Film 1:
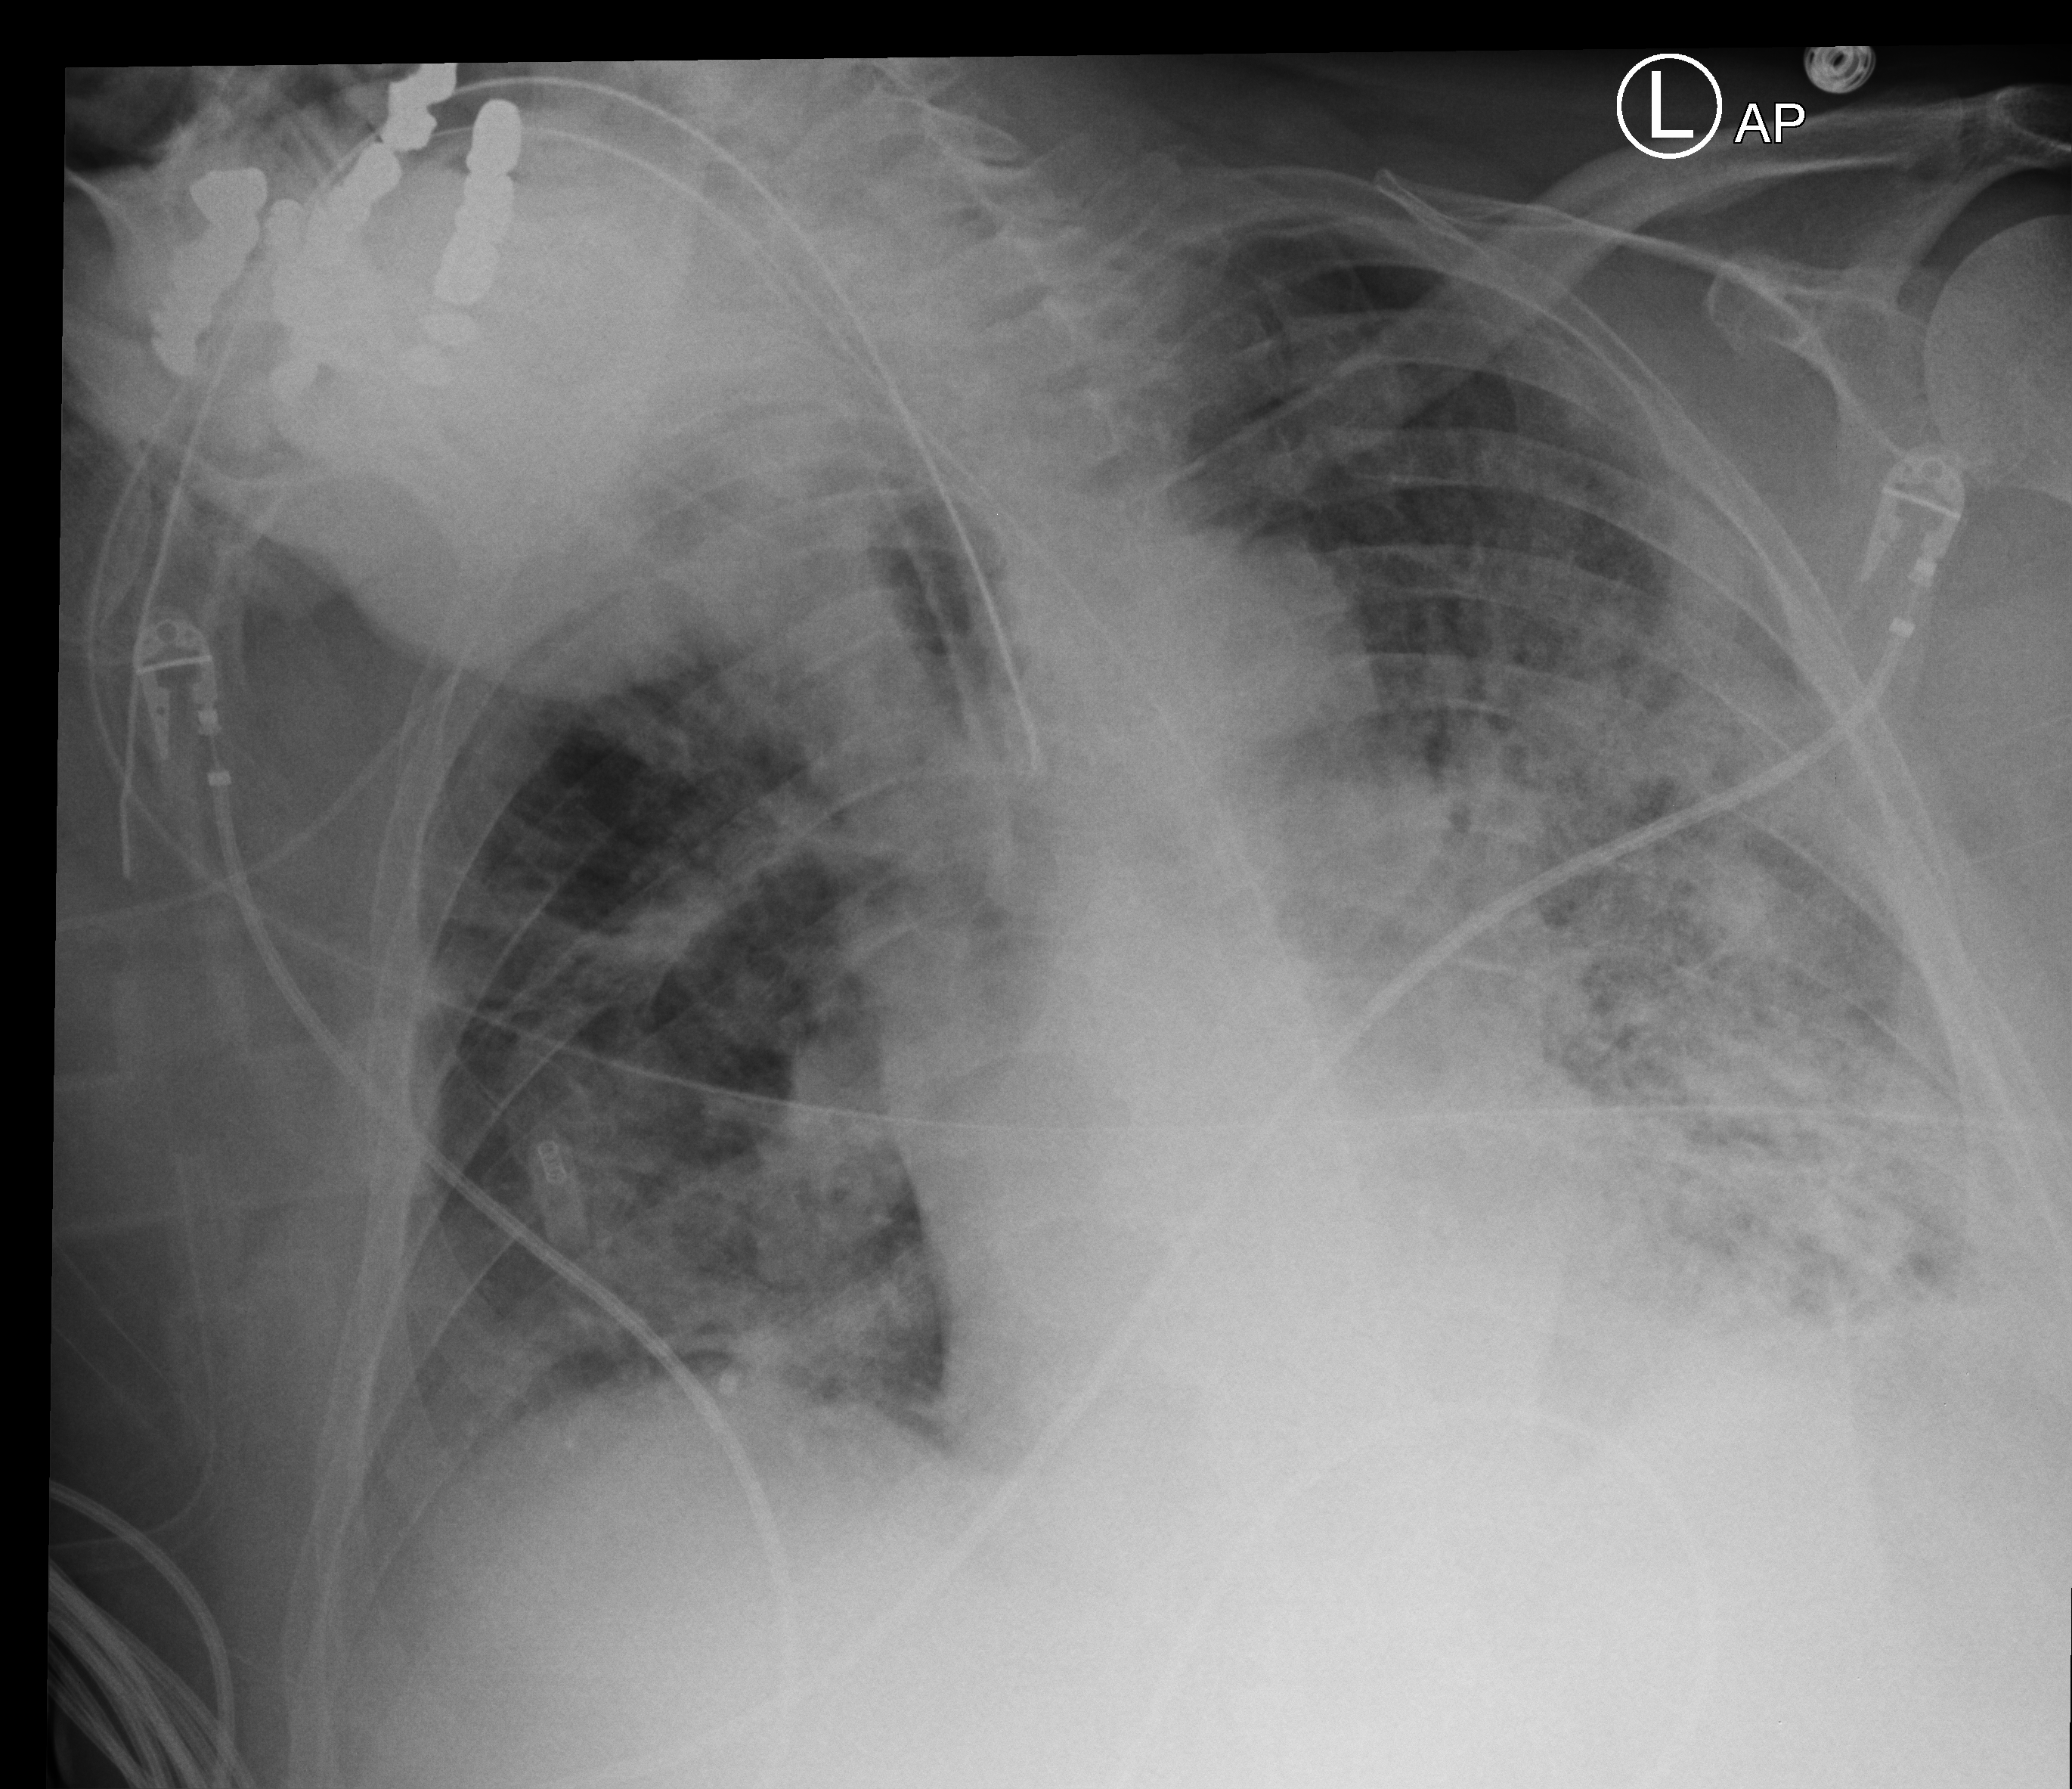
Chest X-ray, frontal view.
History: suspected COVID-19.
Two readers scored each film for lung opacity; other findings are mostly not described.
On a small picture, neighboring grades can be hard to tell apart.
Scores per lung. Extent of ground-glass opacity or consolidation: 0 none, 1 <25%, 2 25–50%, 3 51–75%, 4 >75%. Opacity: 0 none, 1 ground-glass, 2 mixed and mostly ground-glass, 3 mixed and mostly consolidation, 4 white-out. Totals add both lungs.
{"reads": [{"right_extent": 4, "right_opacity": 3, "left_extent": 4, "left_opacity": 3}, {"right_extent": 4, "right_opacity": 3, "left_extent": 4, "left_opacity": 3}]}
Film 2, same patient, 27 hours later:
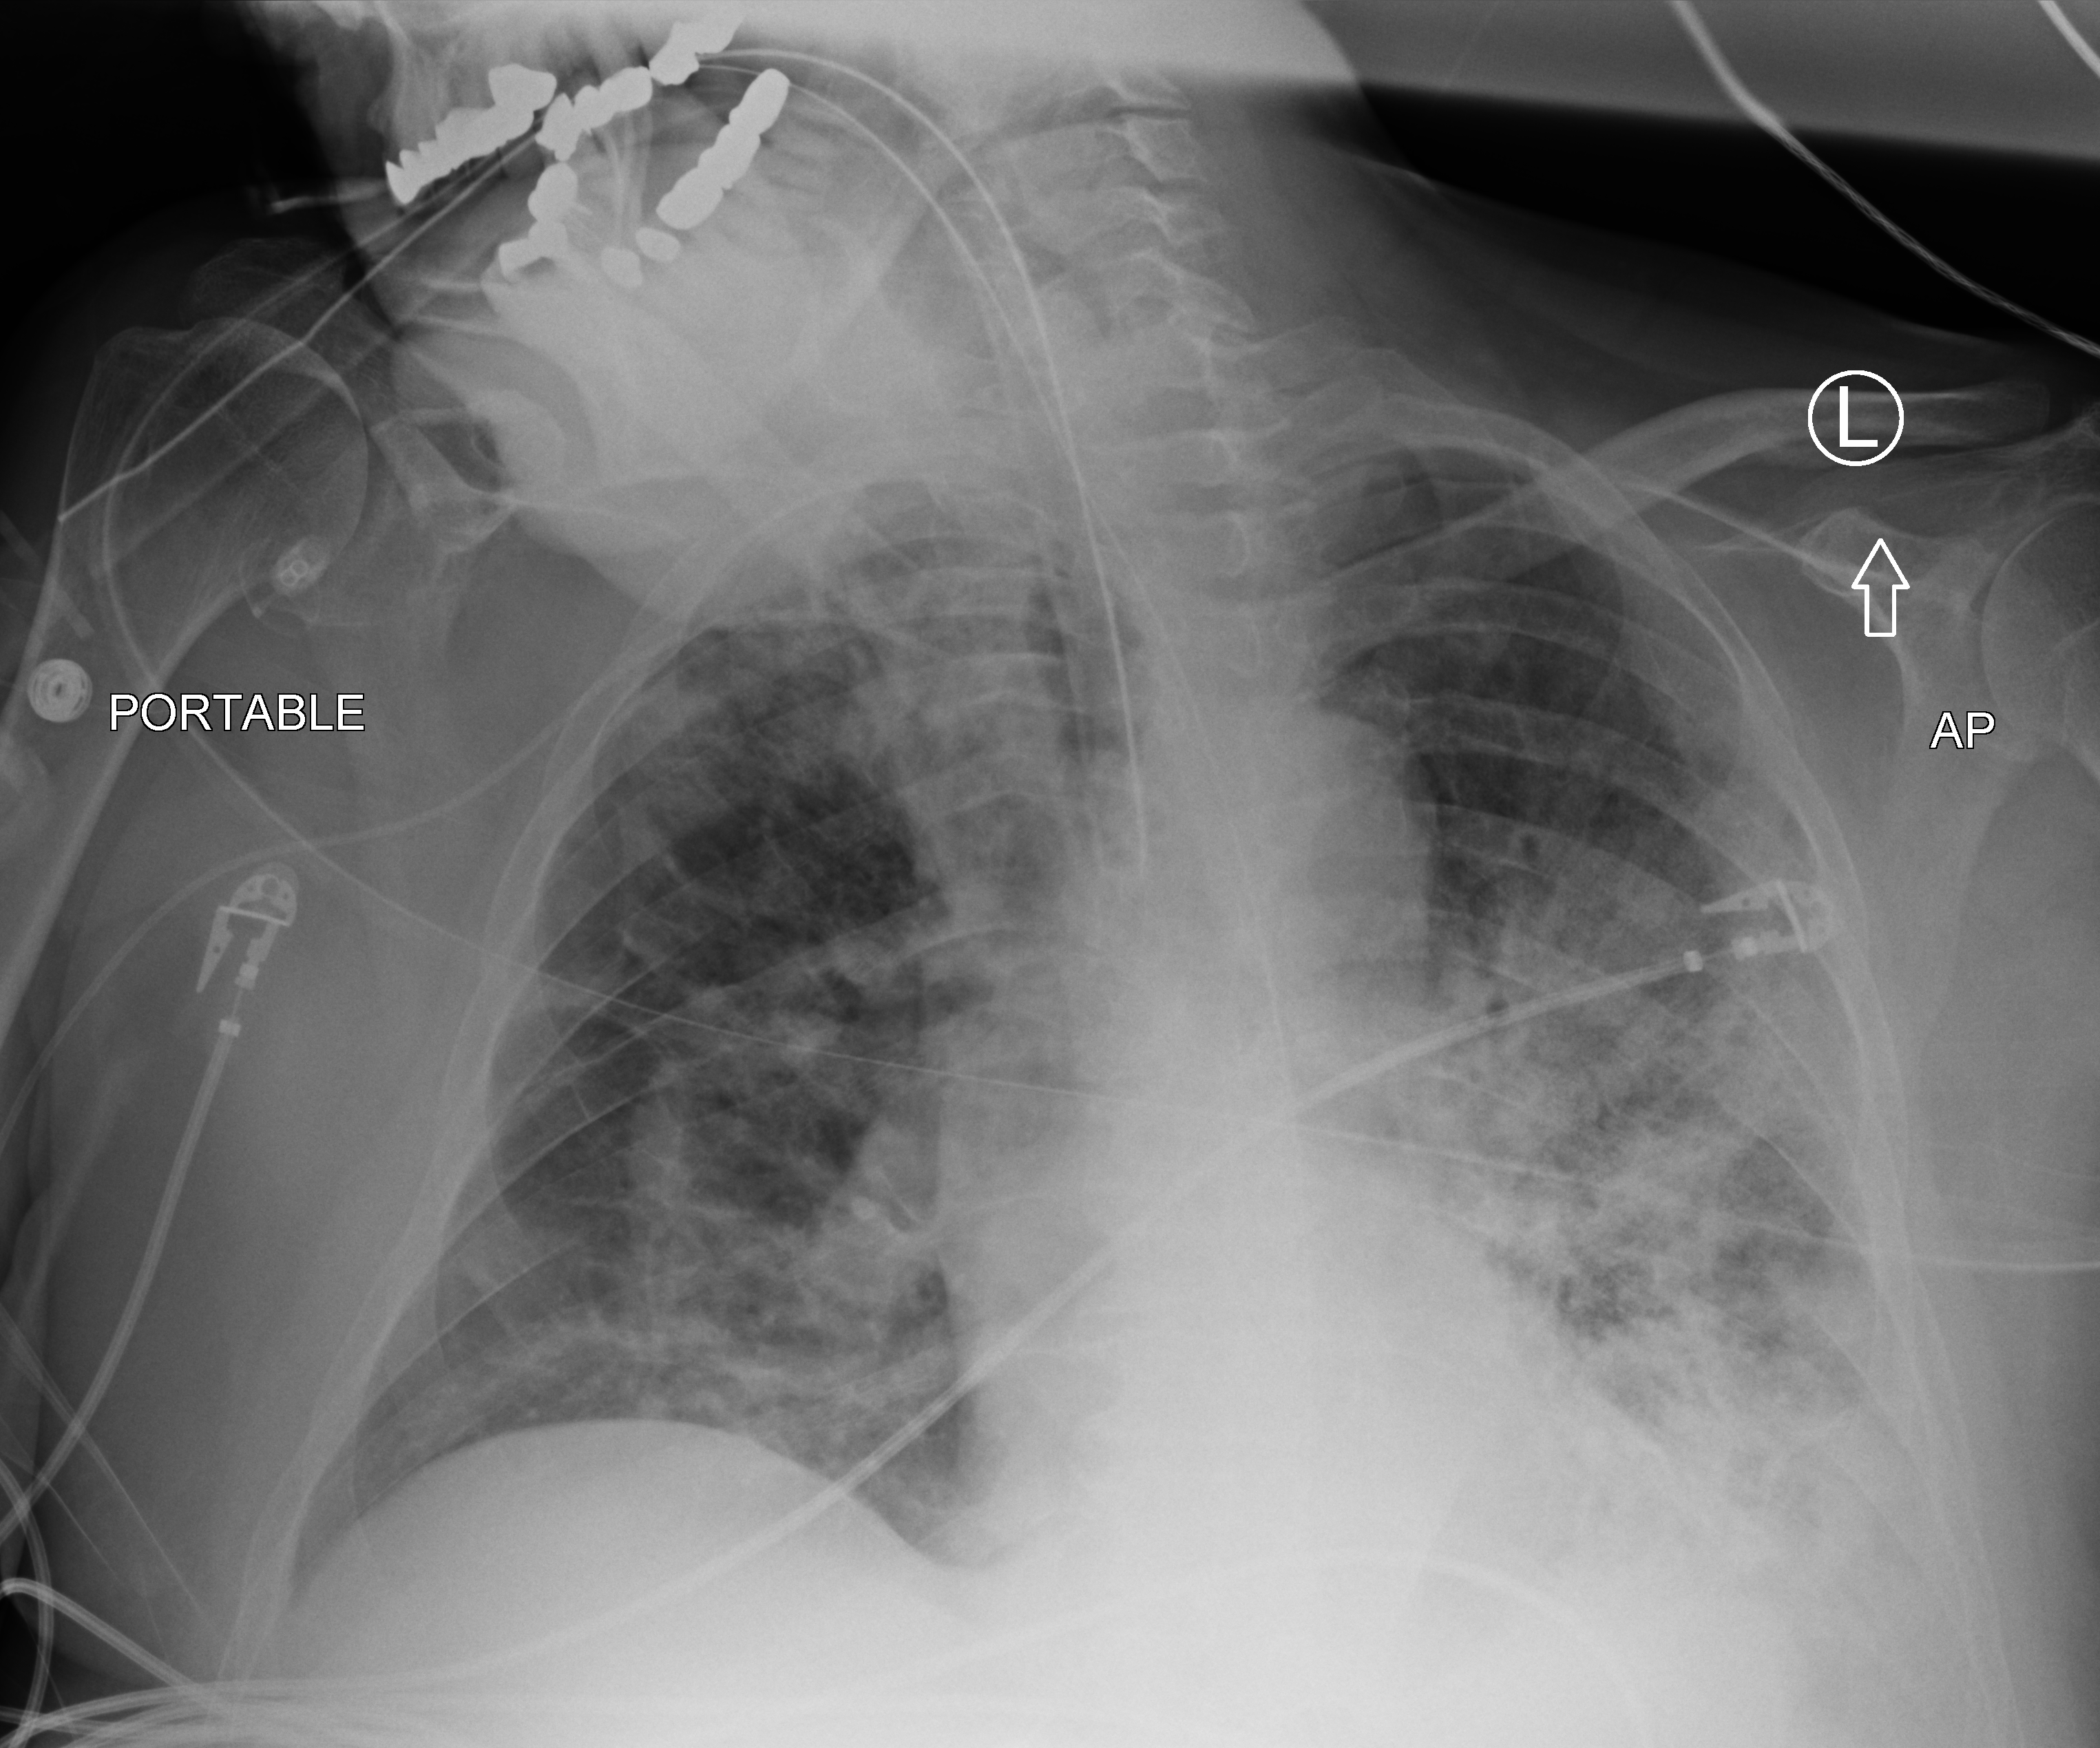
{"reads": [{"right_extent": 4, "right_opacity": 3, "left_extent": 4, "left_opacity": 3}, {"right_extent": 4, "right_opacity": 3, "left_extent": 4, "left_opacity": 3}]}
The first and last films have the same mean total extent, 8 of 8.